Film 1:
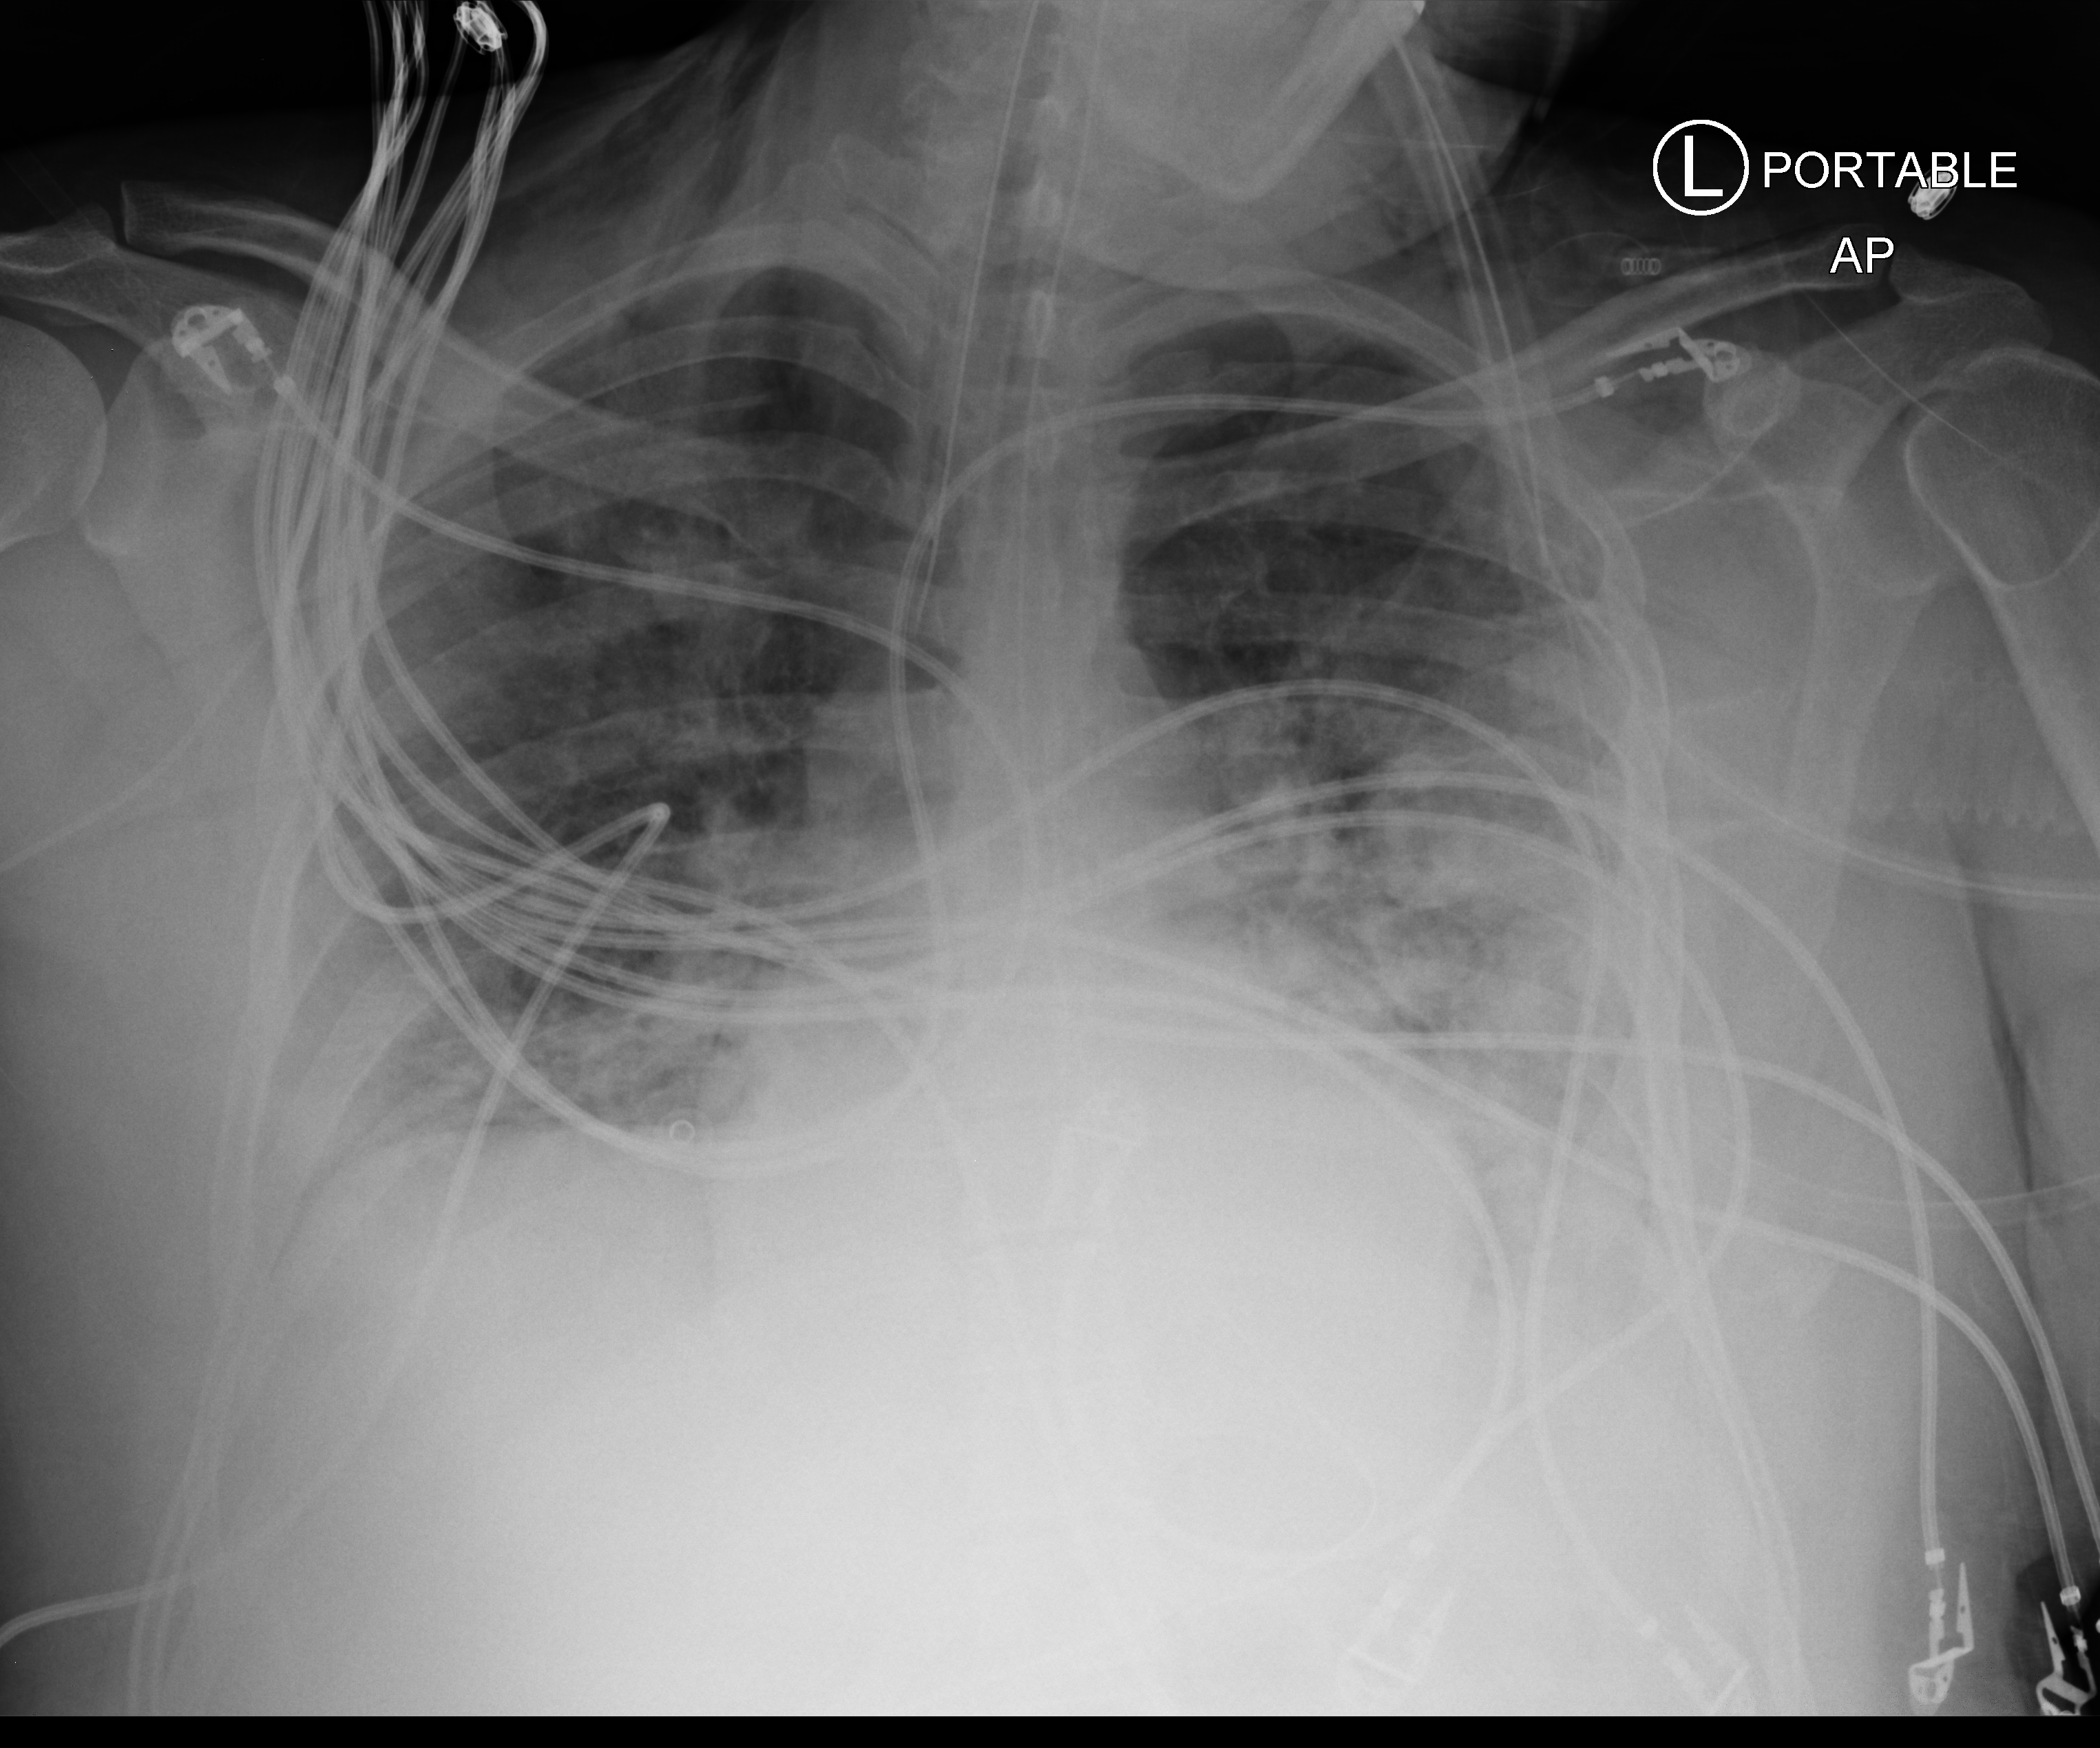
Frontal chest radiograph.
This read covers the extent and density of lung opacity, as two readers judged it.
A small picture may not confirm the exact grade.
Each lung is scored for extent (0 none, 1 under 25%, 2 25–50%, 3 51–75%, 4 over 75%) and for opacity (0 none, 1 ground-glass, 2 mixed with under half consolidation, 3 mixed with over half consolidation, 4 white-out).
Reader 1: extent right 2, left 2 (total 4); opacity right 2, left 3 (total 5).
Reader 2: extent right 1, left 3 (total 4); opacity right 2, left 3 (total 5).
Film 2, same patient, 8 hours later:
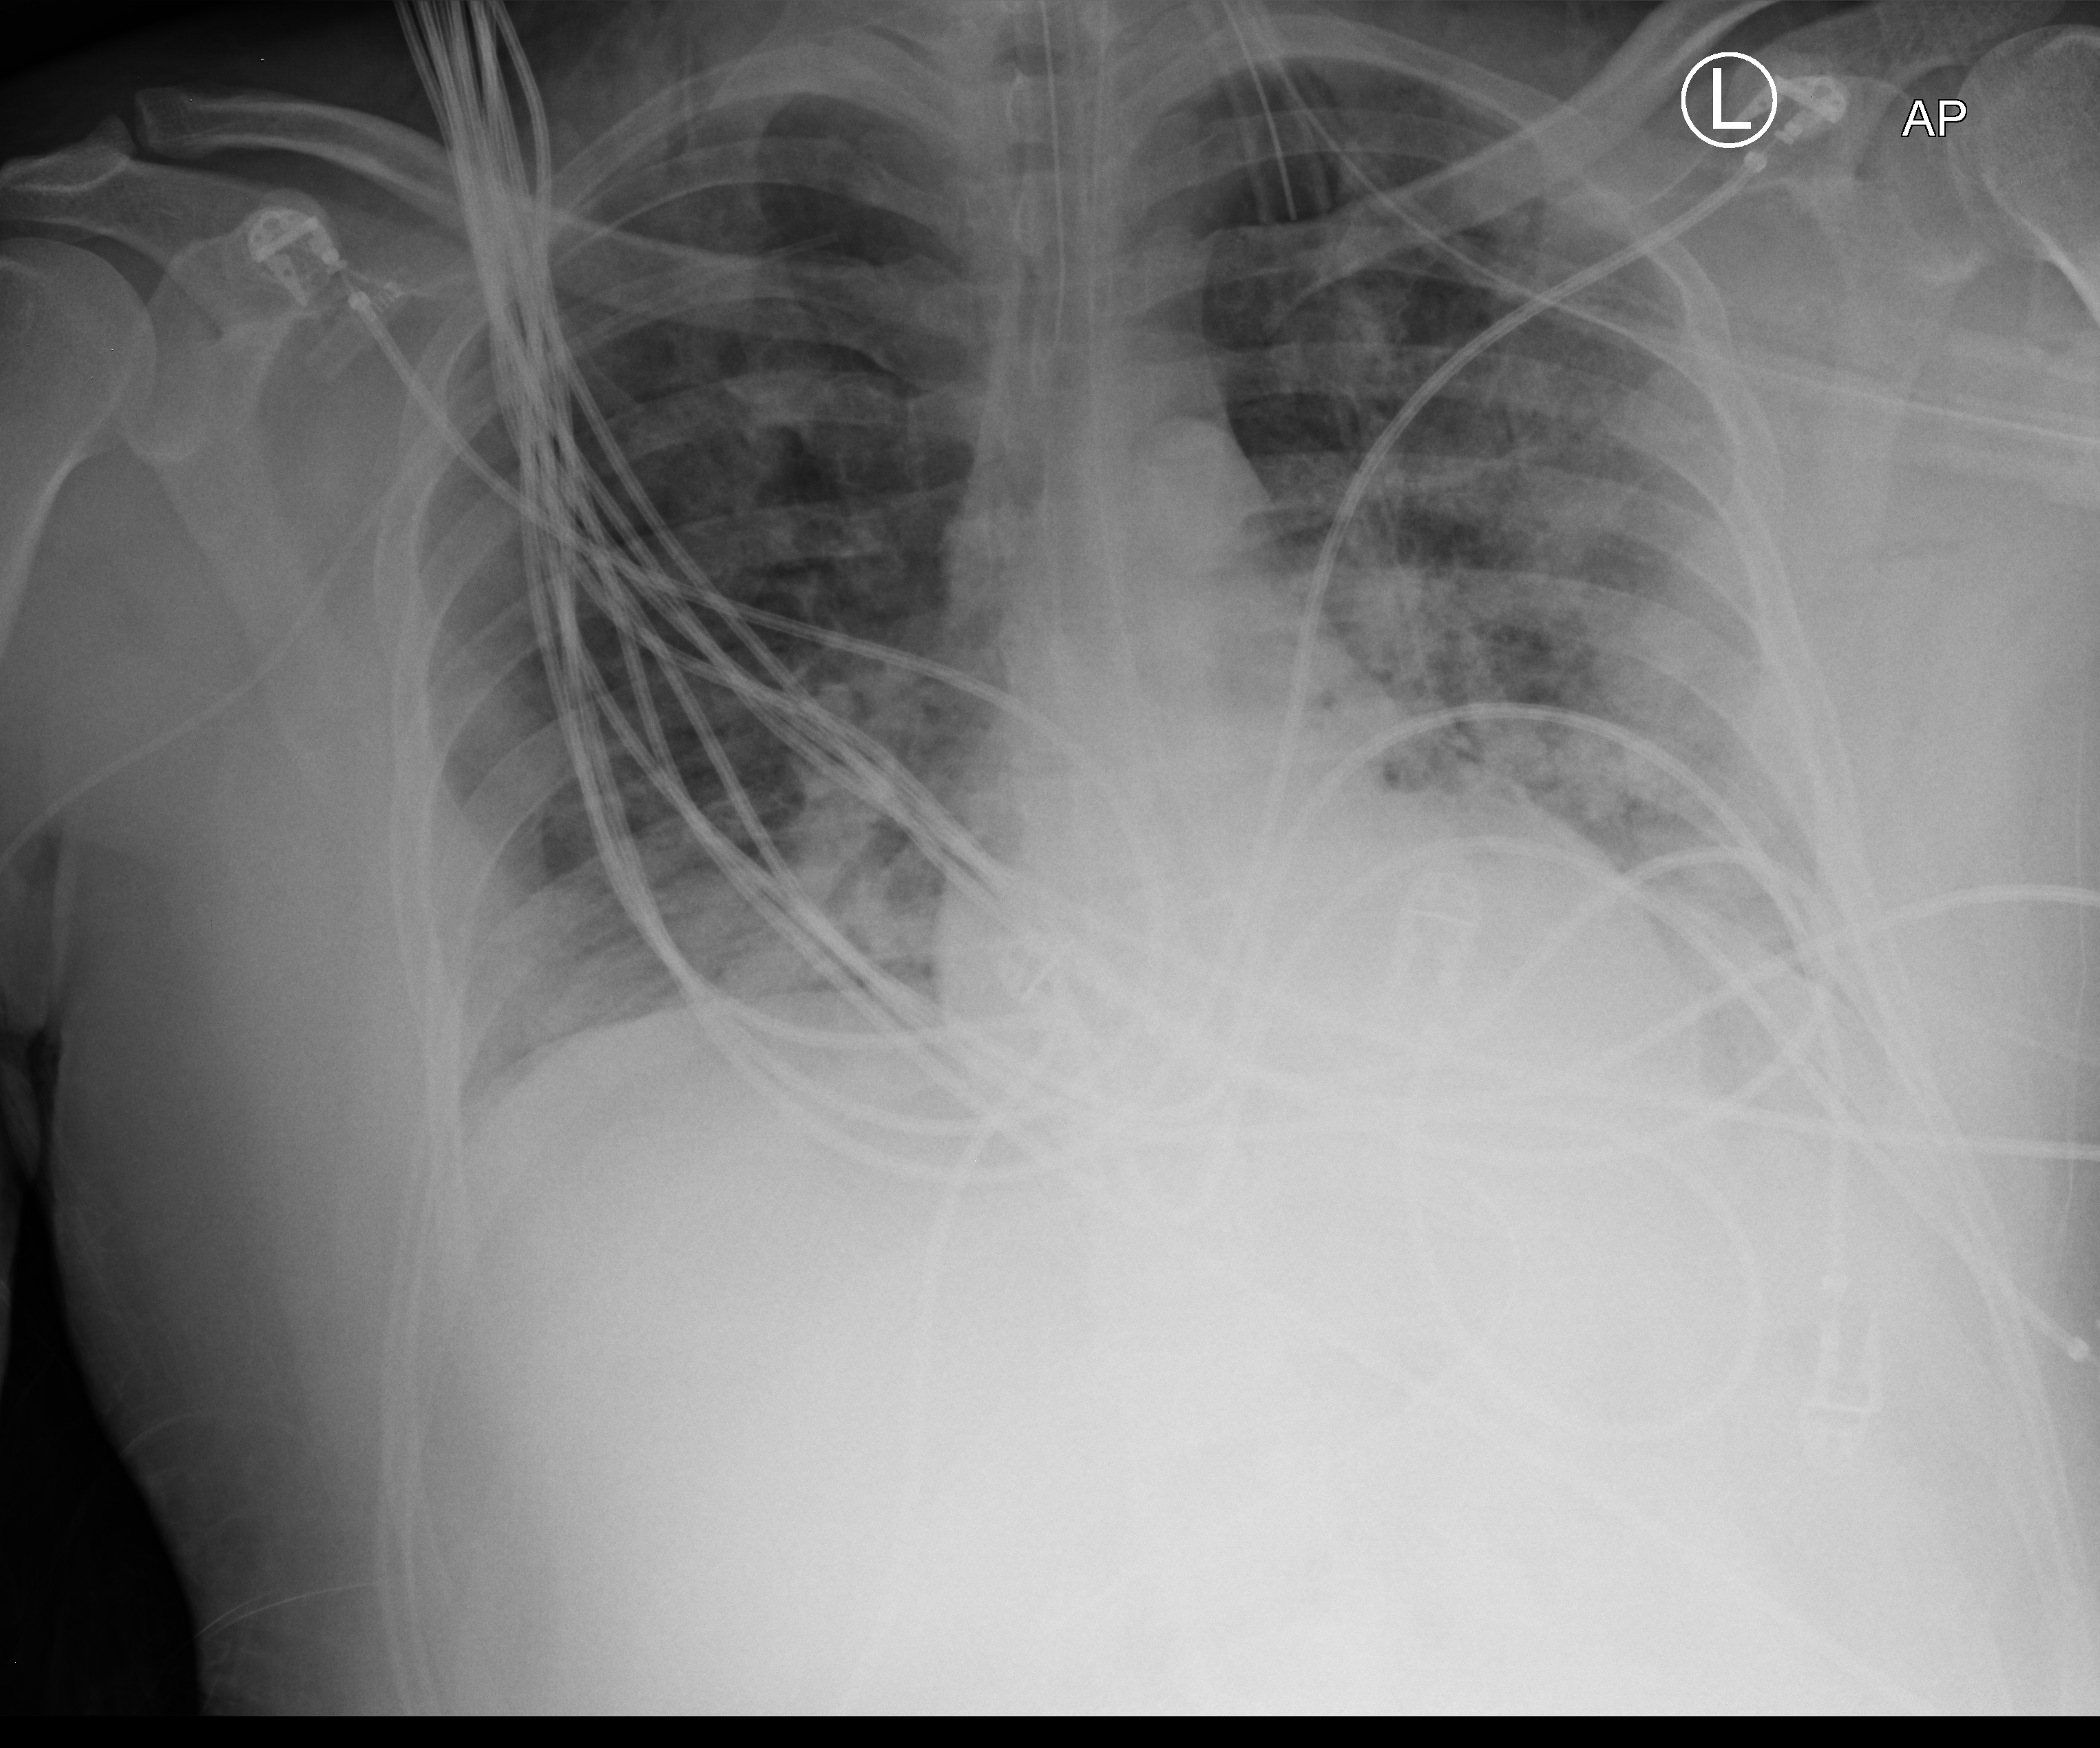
Reader 1: extent right 1, left 2 (total 3); opacity right 1, left 2 (total 3).
Reader 2: extent right 1, left 3 (total 4); opacity right 1, left 2 (total 3).
From the first film to the last, mean total extent fell from 4 to 3.5 of 8.